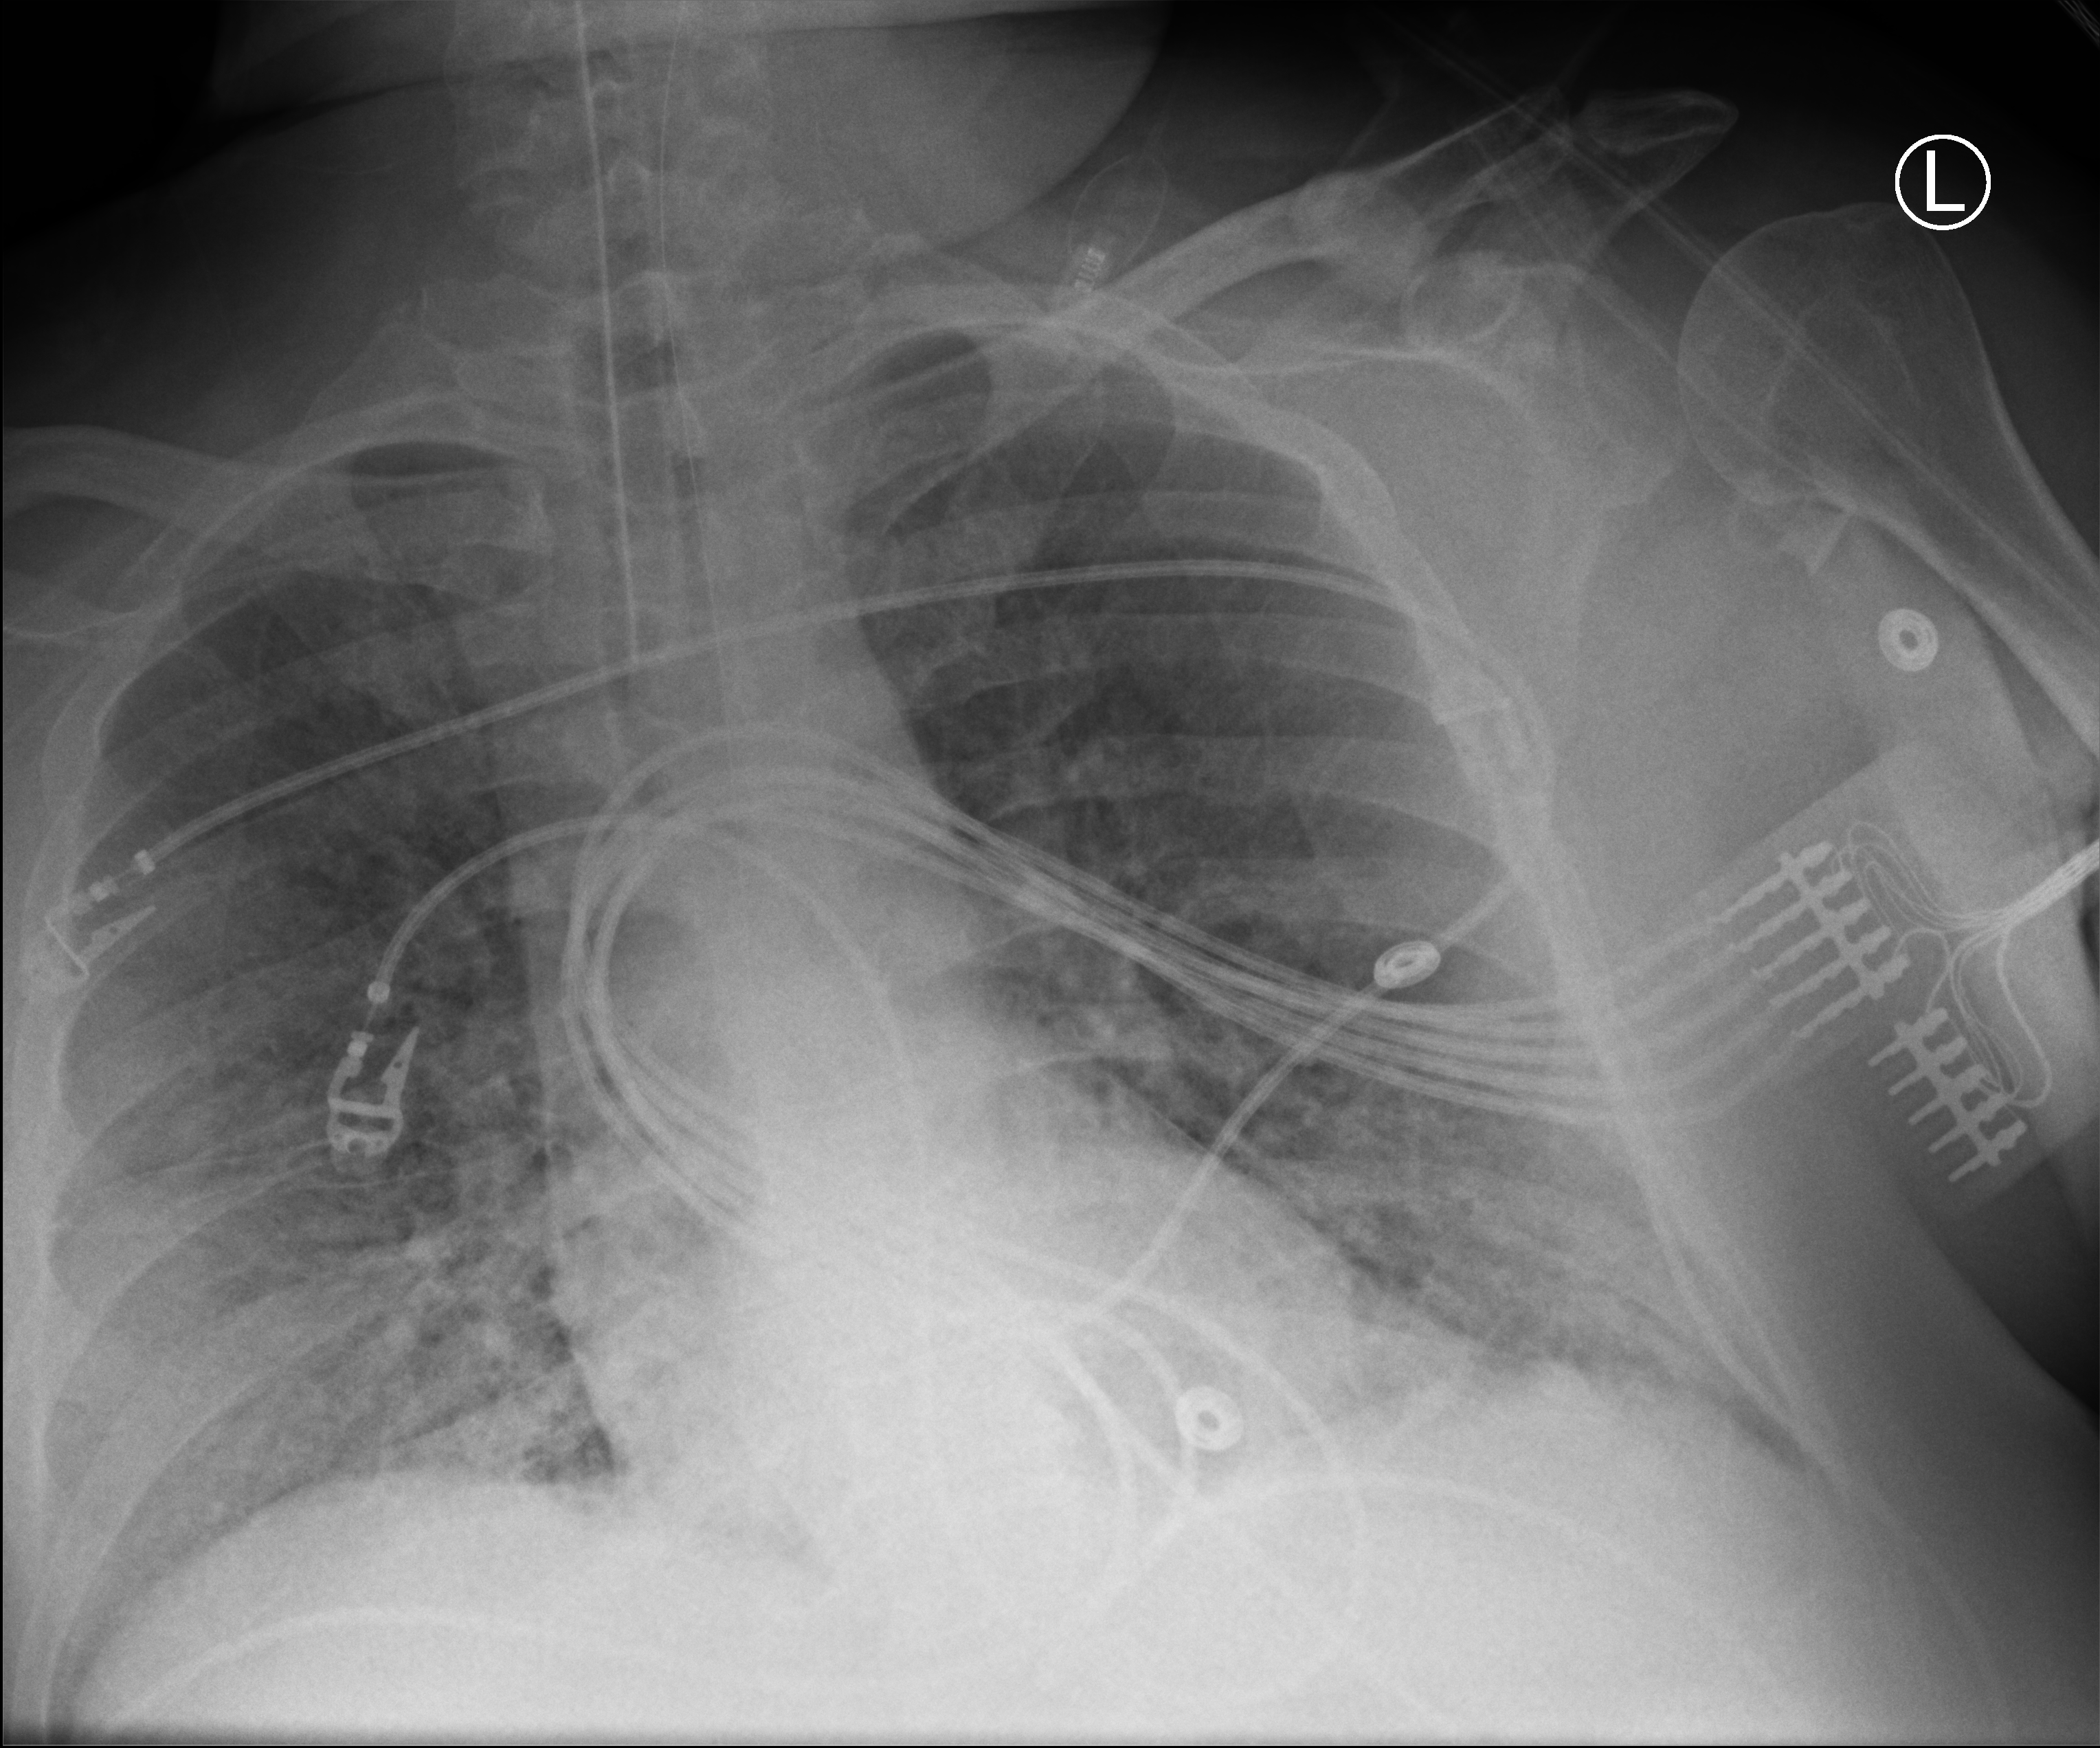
Frontal chest film.
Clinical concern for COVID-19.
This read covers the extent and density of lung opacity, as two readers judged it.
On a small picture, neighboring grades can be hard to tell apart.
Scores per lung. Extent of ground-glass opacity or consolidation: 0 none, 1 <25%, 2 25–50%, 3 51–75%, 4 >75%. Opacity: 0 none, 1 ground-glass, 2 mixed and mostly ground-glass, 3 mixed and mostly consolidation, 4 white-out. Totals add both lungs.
Reader 1: extent right 3, left 1 (total 4); opacity right 2, left 1 (total 3).
Reader 2: extent right 3, left 2 (total 5); opacity right 2, left 2 (total 4).